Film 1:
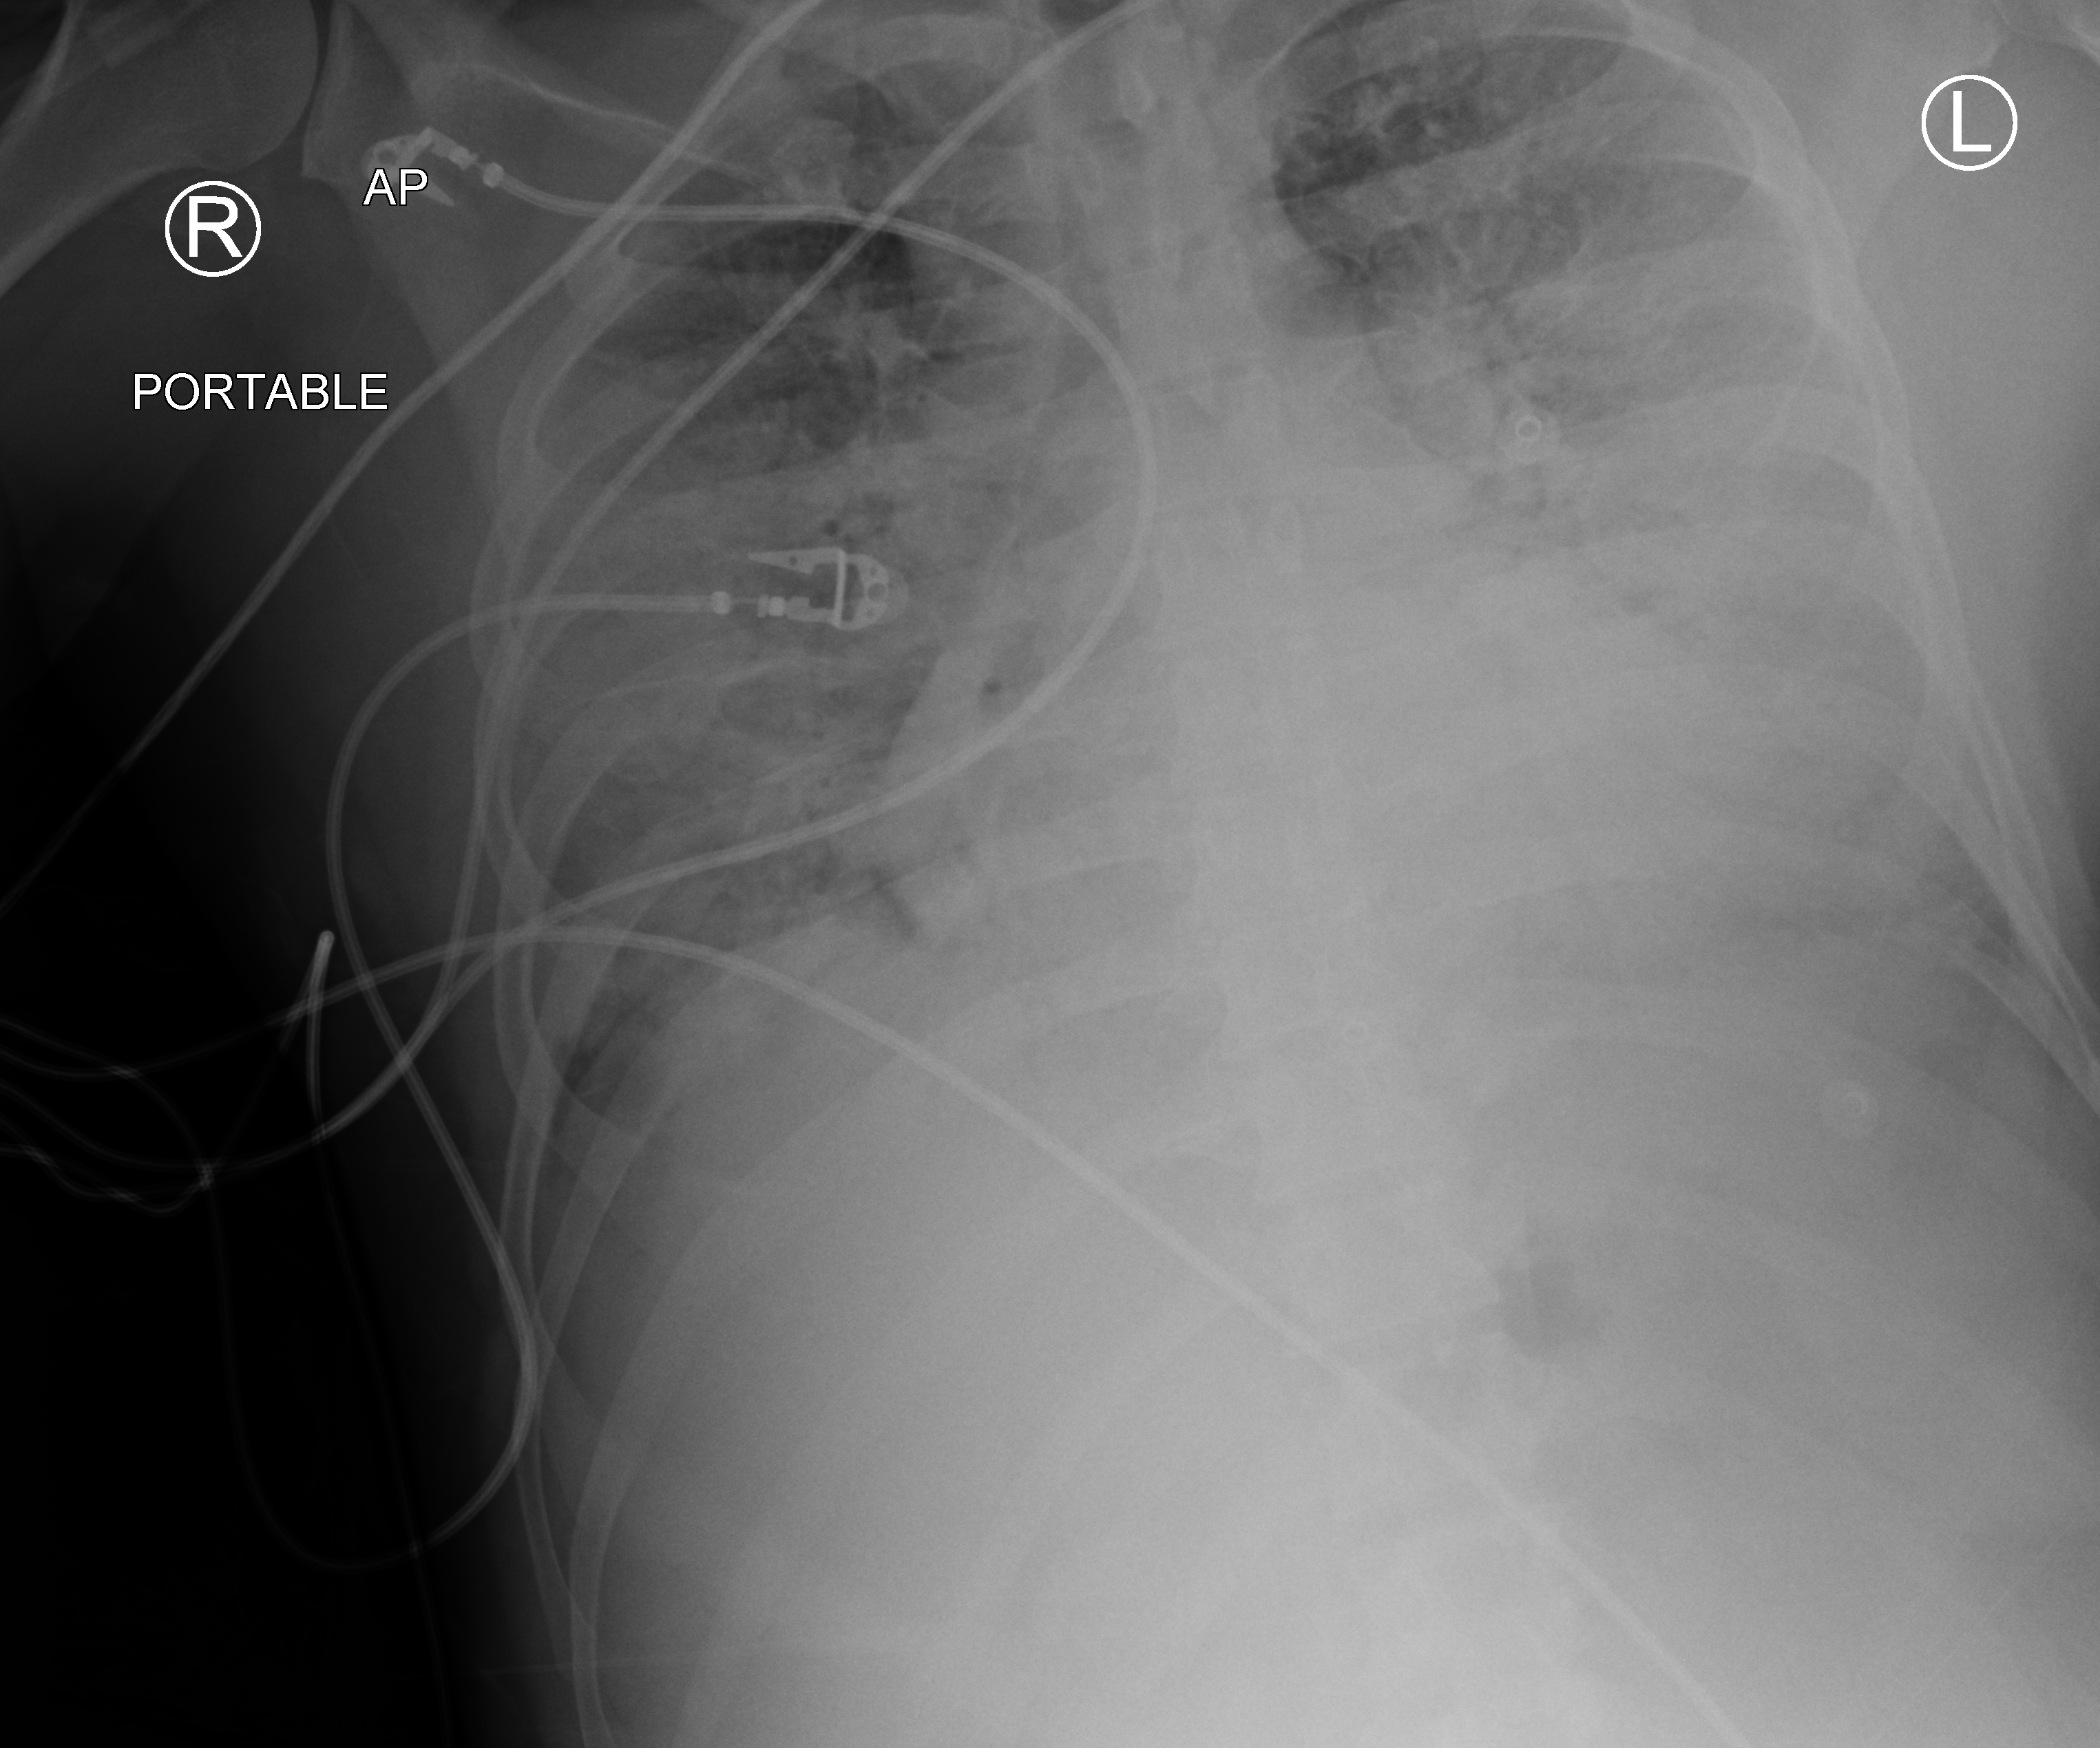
Frontal chest film.
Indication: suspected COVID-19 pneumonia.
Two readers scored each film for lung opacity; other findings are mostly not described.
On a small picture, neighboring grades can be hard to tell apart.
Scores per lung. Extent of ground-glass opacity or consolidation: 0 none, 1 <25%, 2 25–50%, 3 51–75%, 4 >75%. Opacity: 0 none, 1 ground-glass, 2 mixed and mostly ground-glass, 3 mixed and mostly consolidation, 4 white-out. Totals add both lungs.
Reader 1: extent right 4, left 4 (total 8); opacity right 3, left 4 (total 7).
Reader 2: extent right 3, left 4 (total 7); opacity right 3, left 3 (total 6).
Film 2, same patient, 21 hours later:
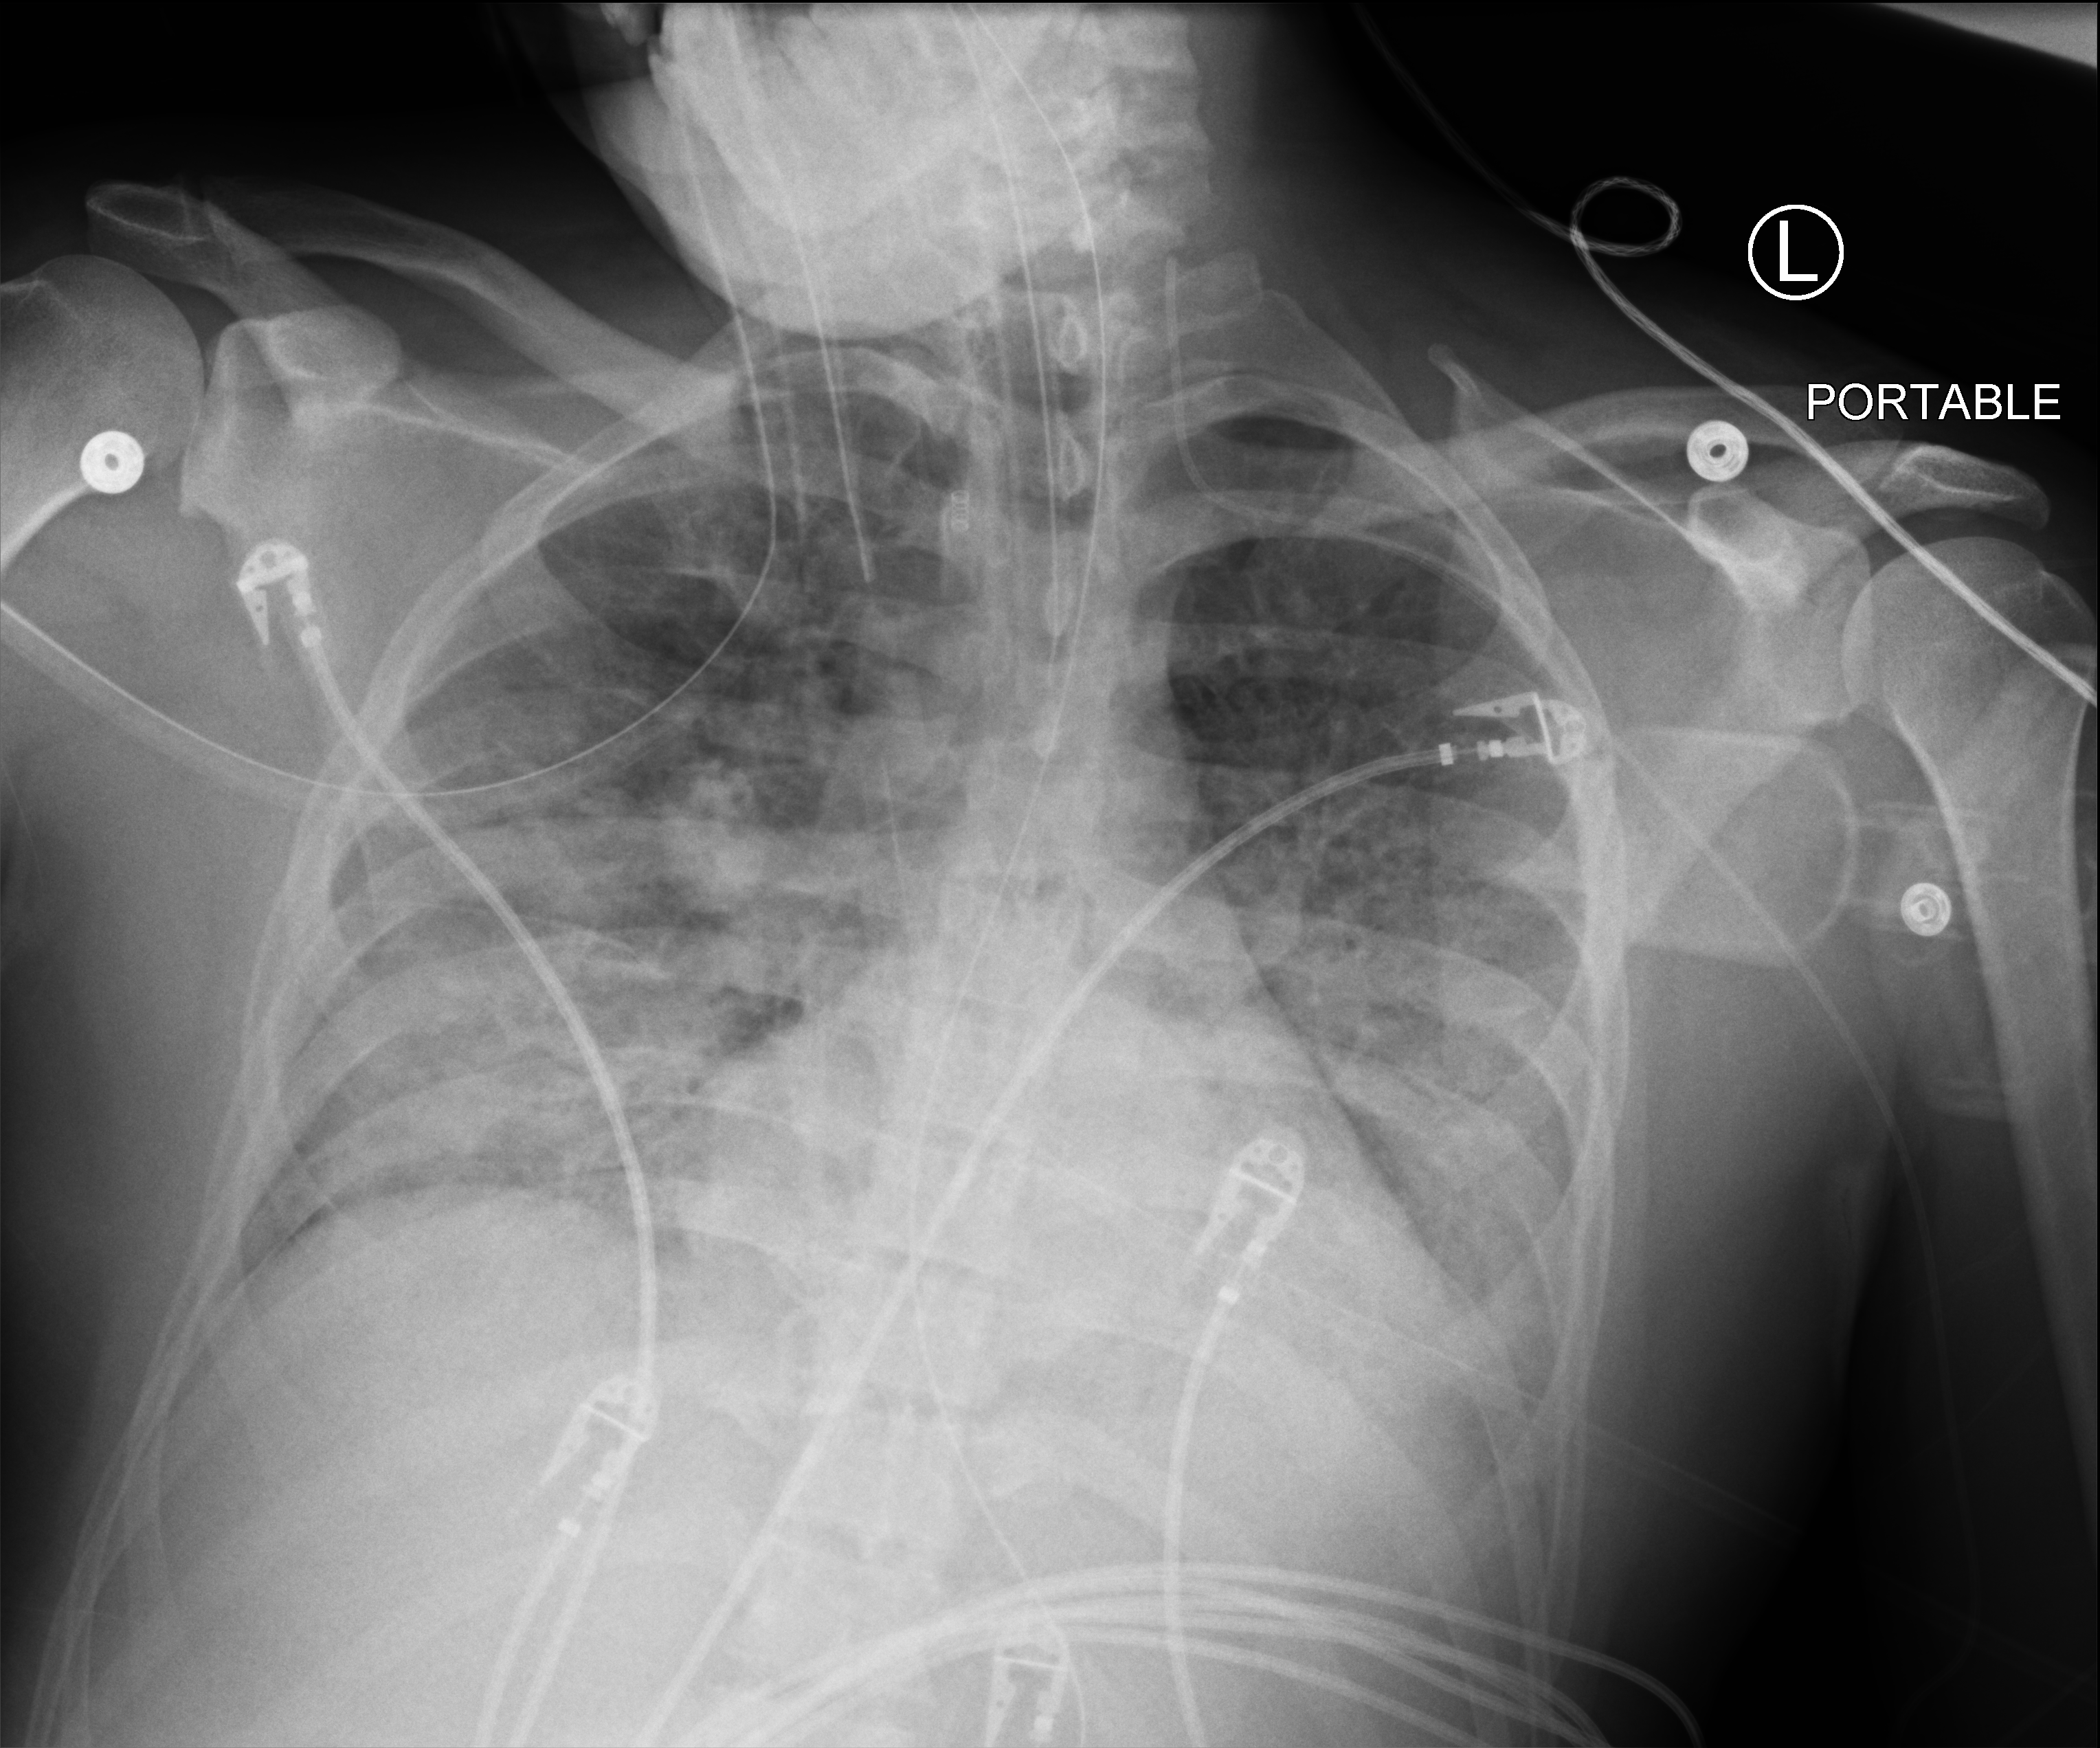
Reader 1: extent right 4, left 3 (total 7); opacity right 3, left 3 (total 6).
Reader 2: extent right 4, left 3 (total 7); opacity right 3, left 3 (total 6).
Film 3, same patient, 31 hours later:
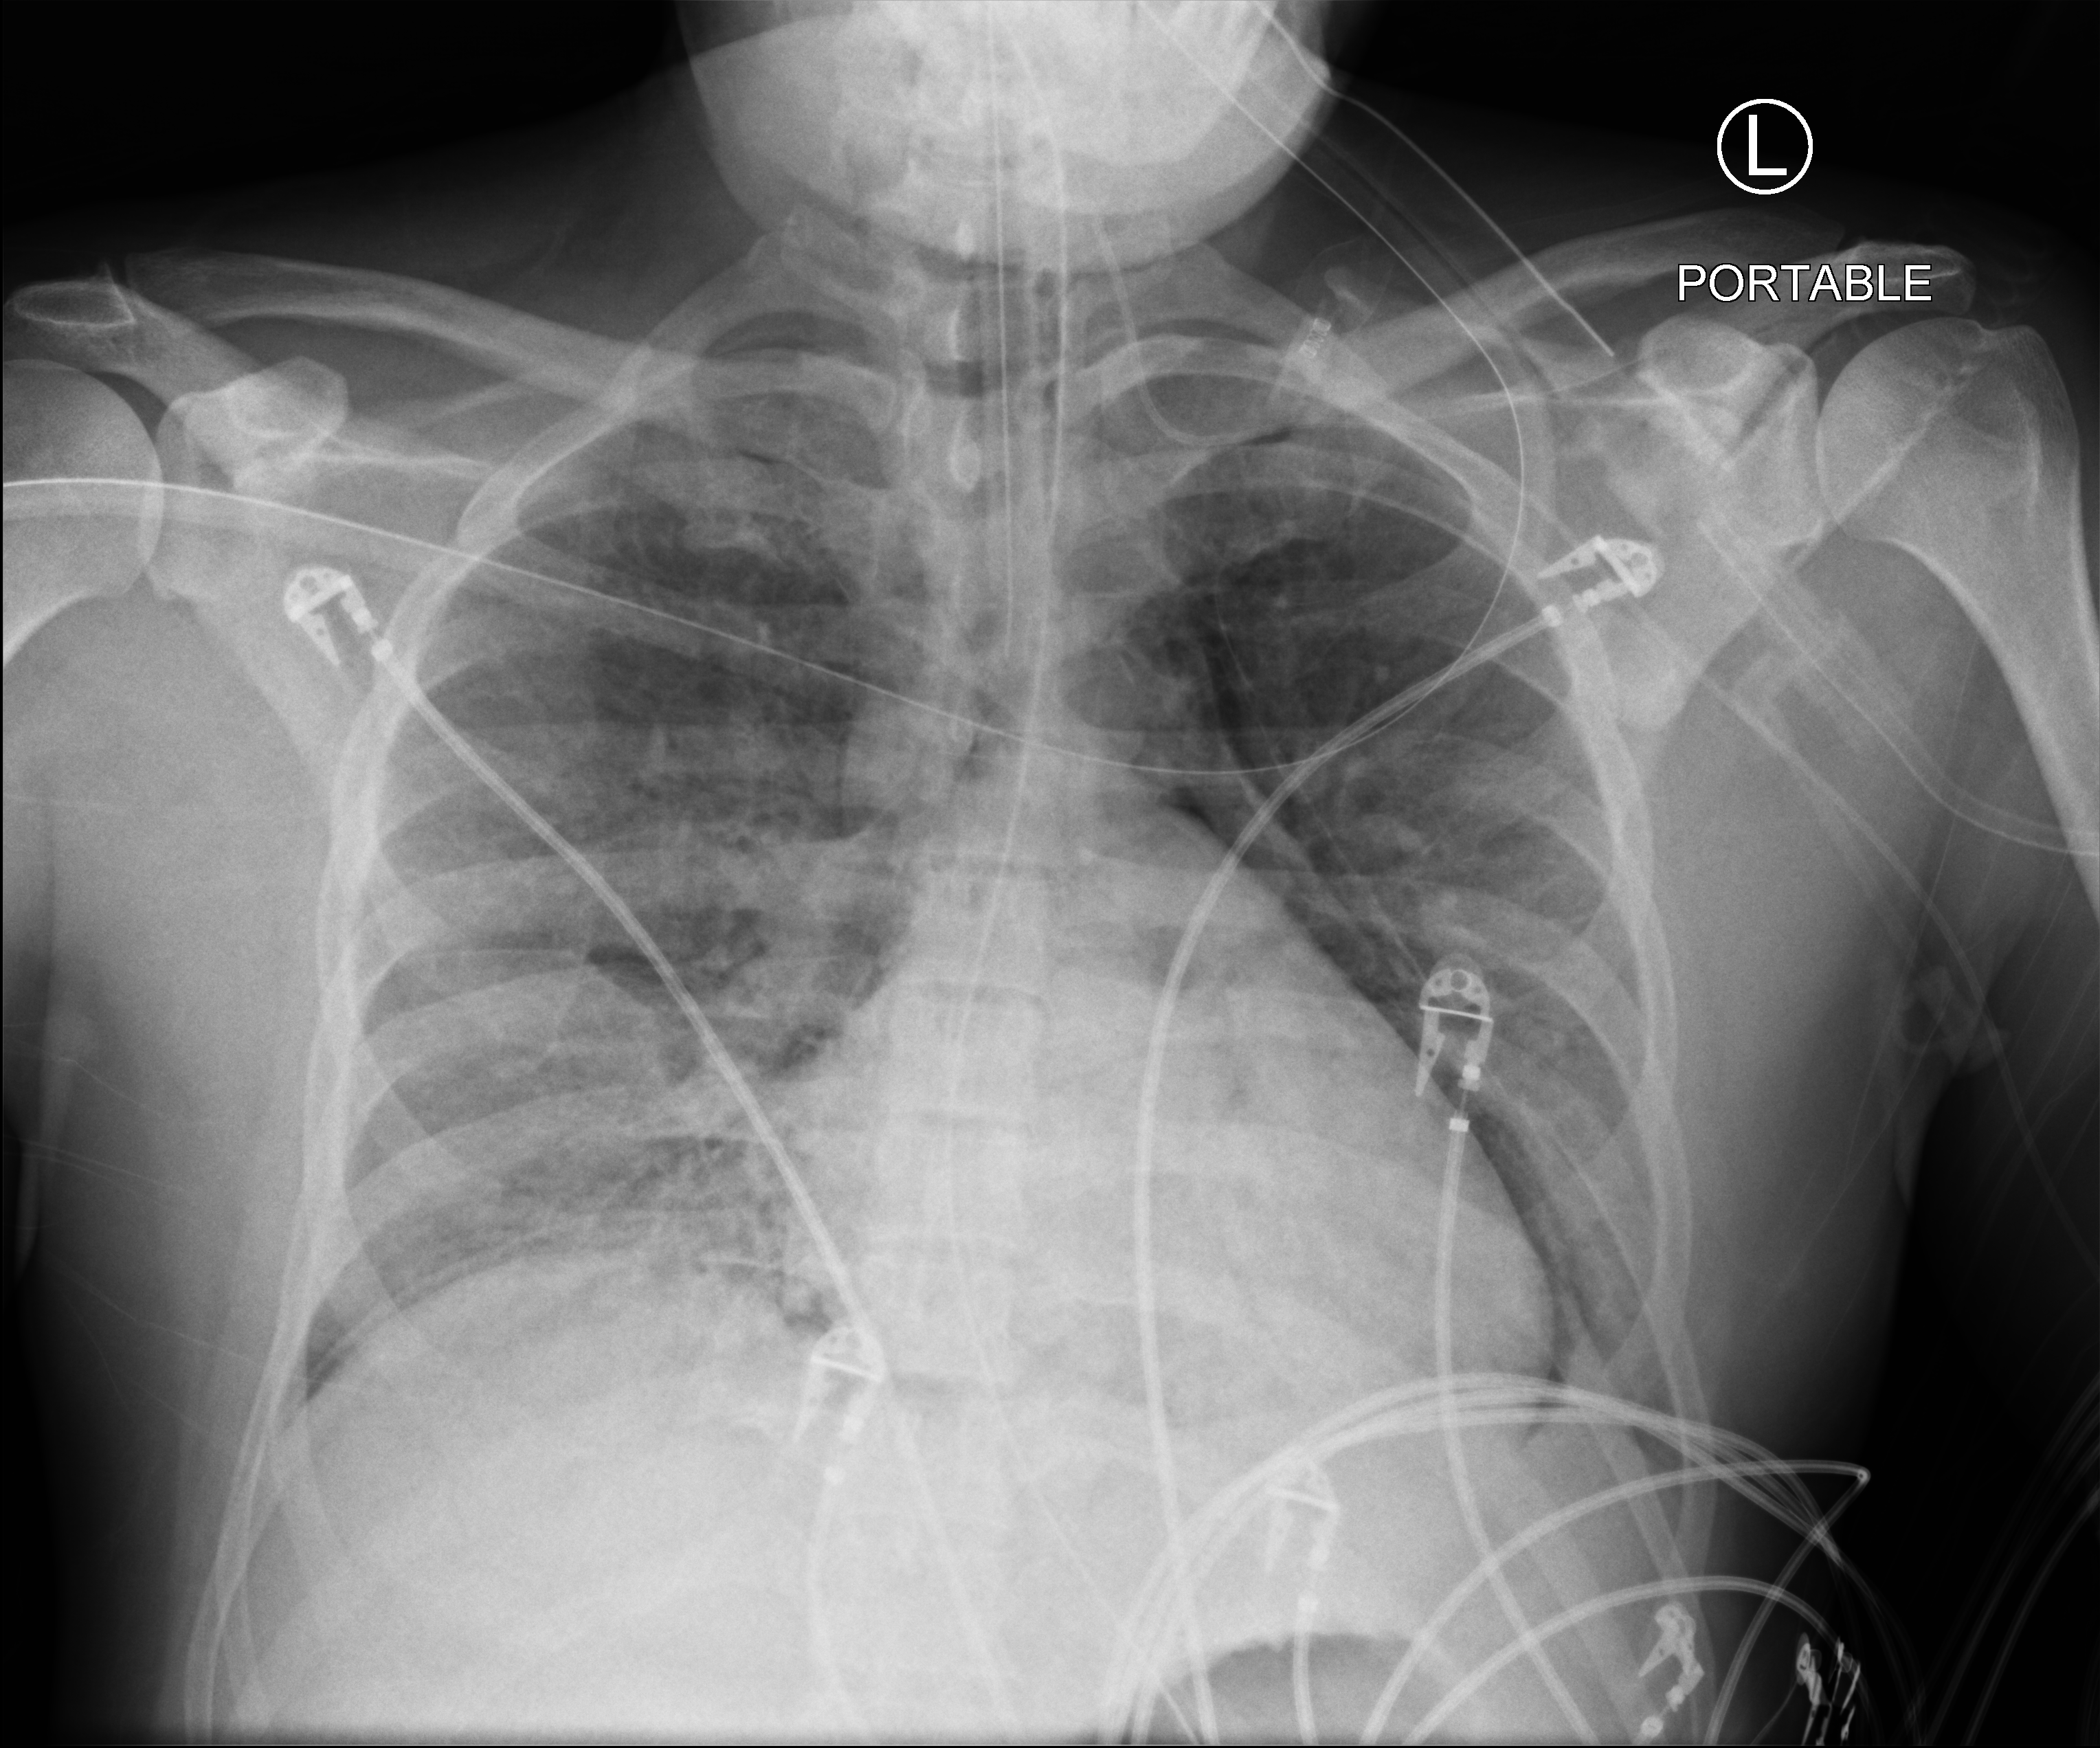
Reader 1: extent right 4, left 3 (total 7); opacity right 3, left 3 (total 6).
Reader 2: extent right 4, left 4 (total 8); opacity right 2, left 2 (total 4).
The first and last films have the same mean total extent, 7.5 of 8.